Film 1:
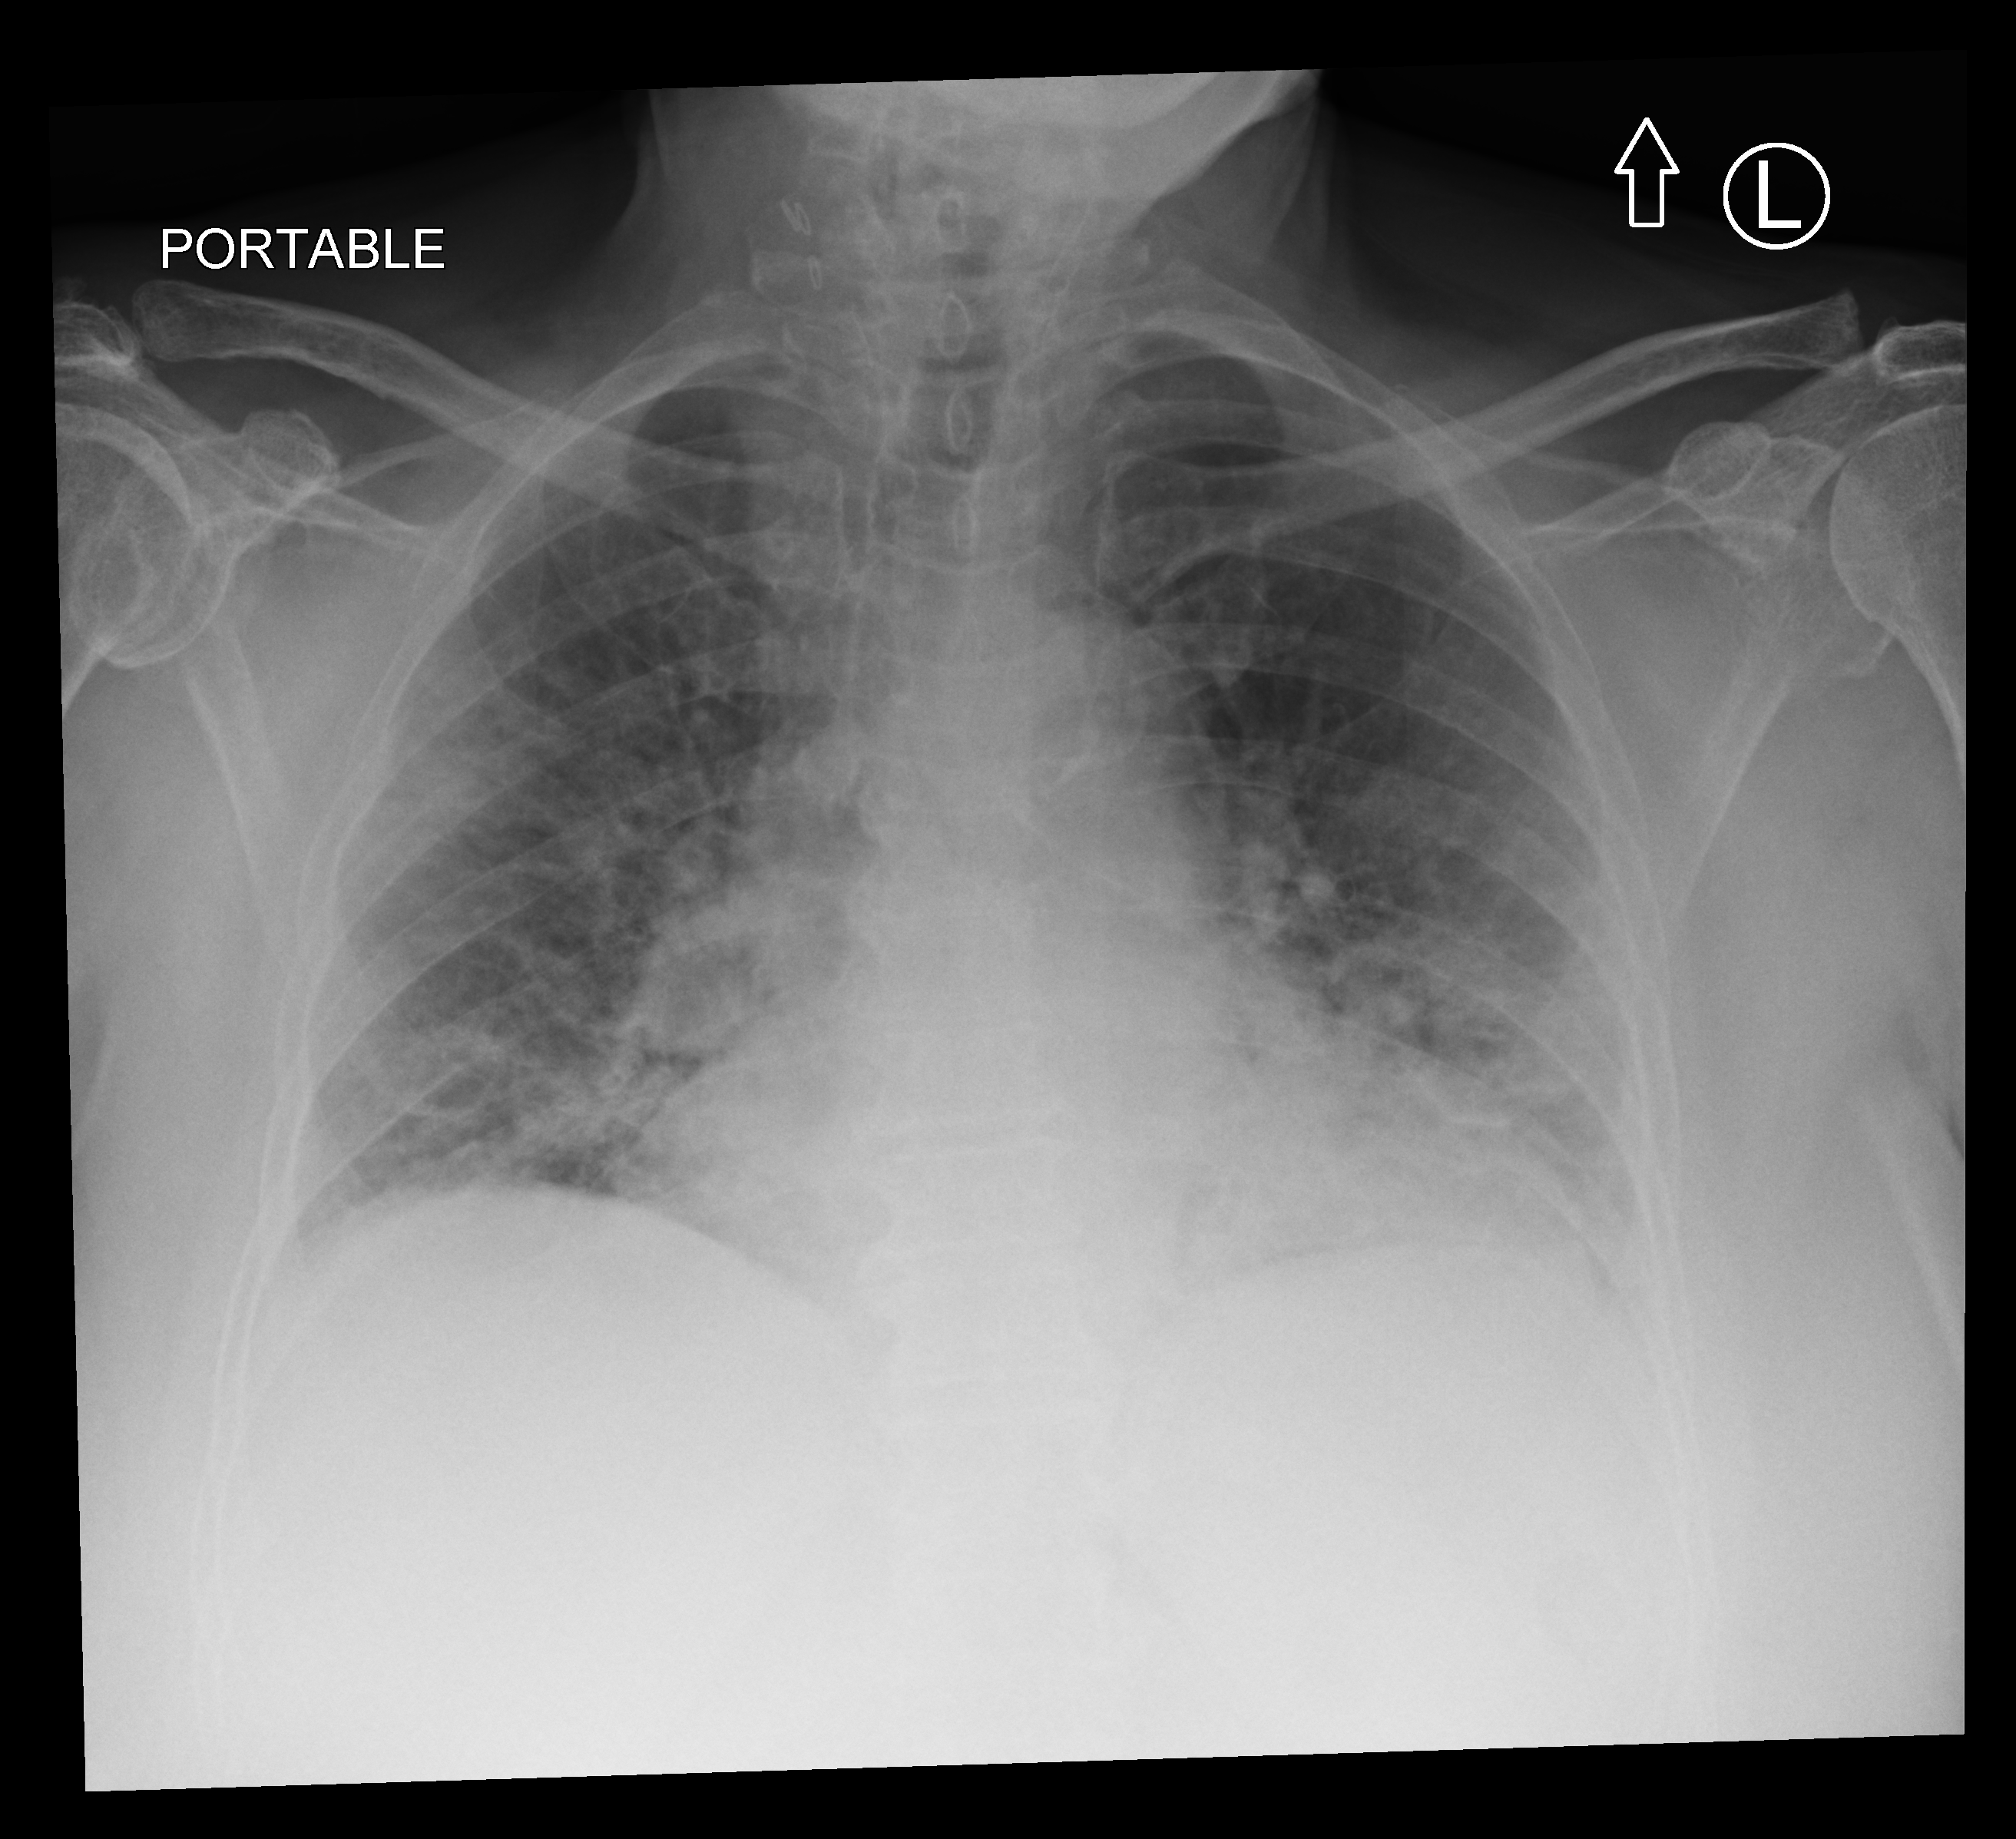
Frontal chest film.
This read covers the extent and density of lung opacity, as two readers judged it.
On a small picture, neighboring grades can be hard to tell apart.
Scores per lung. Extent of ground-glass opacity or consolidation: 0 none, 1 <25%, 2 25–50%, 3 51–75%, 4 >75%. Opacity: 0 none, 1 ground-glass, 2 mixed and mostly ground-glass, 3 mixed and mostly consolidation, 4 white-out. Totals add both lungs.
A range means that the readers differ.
Right lung extent 2–3, opacity 1; left lung extent 2, opacity 1–2. Mean totals: extent 4.5 of 8, opacity 2.5 of 8.
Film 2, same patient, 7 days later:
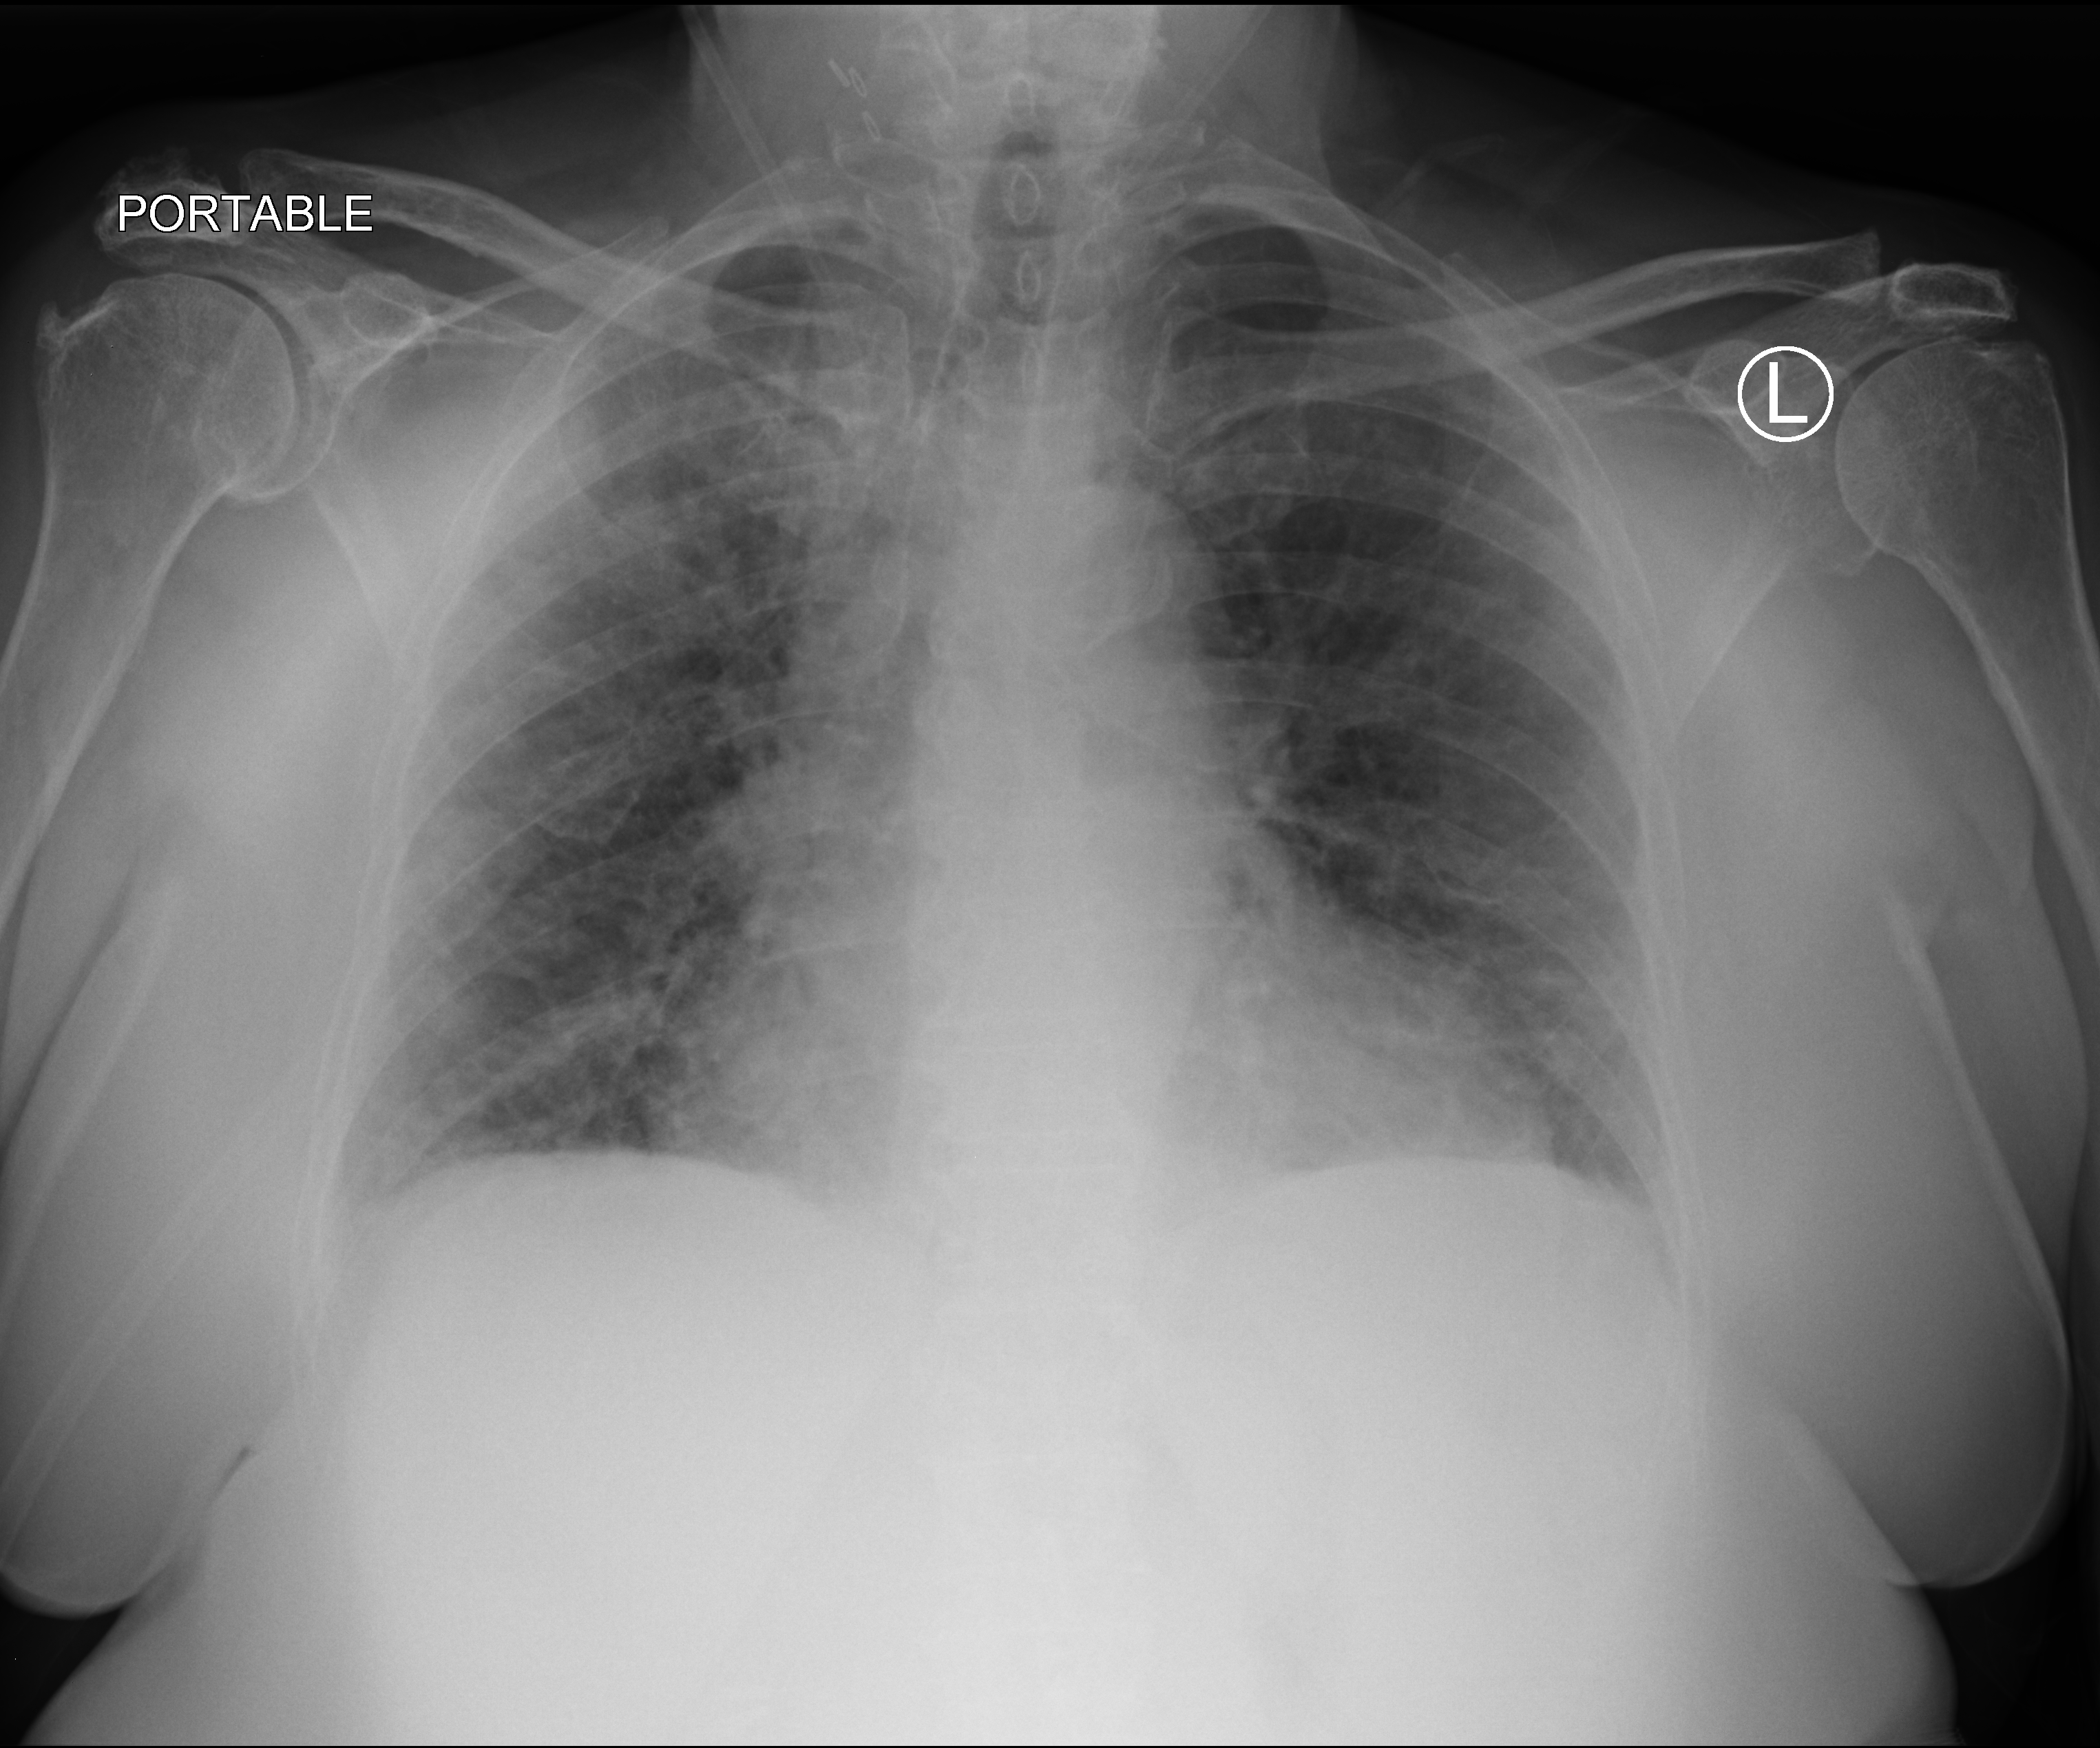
Right lung extent 3–4, opacity 1; left lung extent 2, opacity 1. Mean totals: extent 5.5 of 8, opacity 2 of 8.
Mean total extent rose from 4.5 of 8 on the first film to 5.5 on the last.